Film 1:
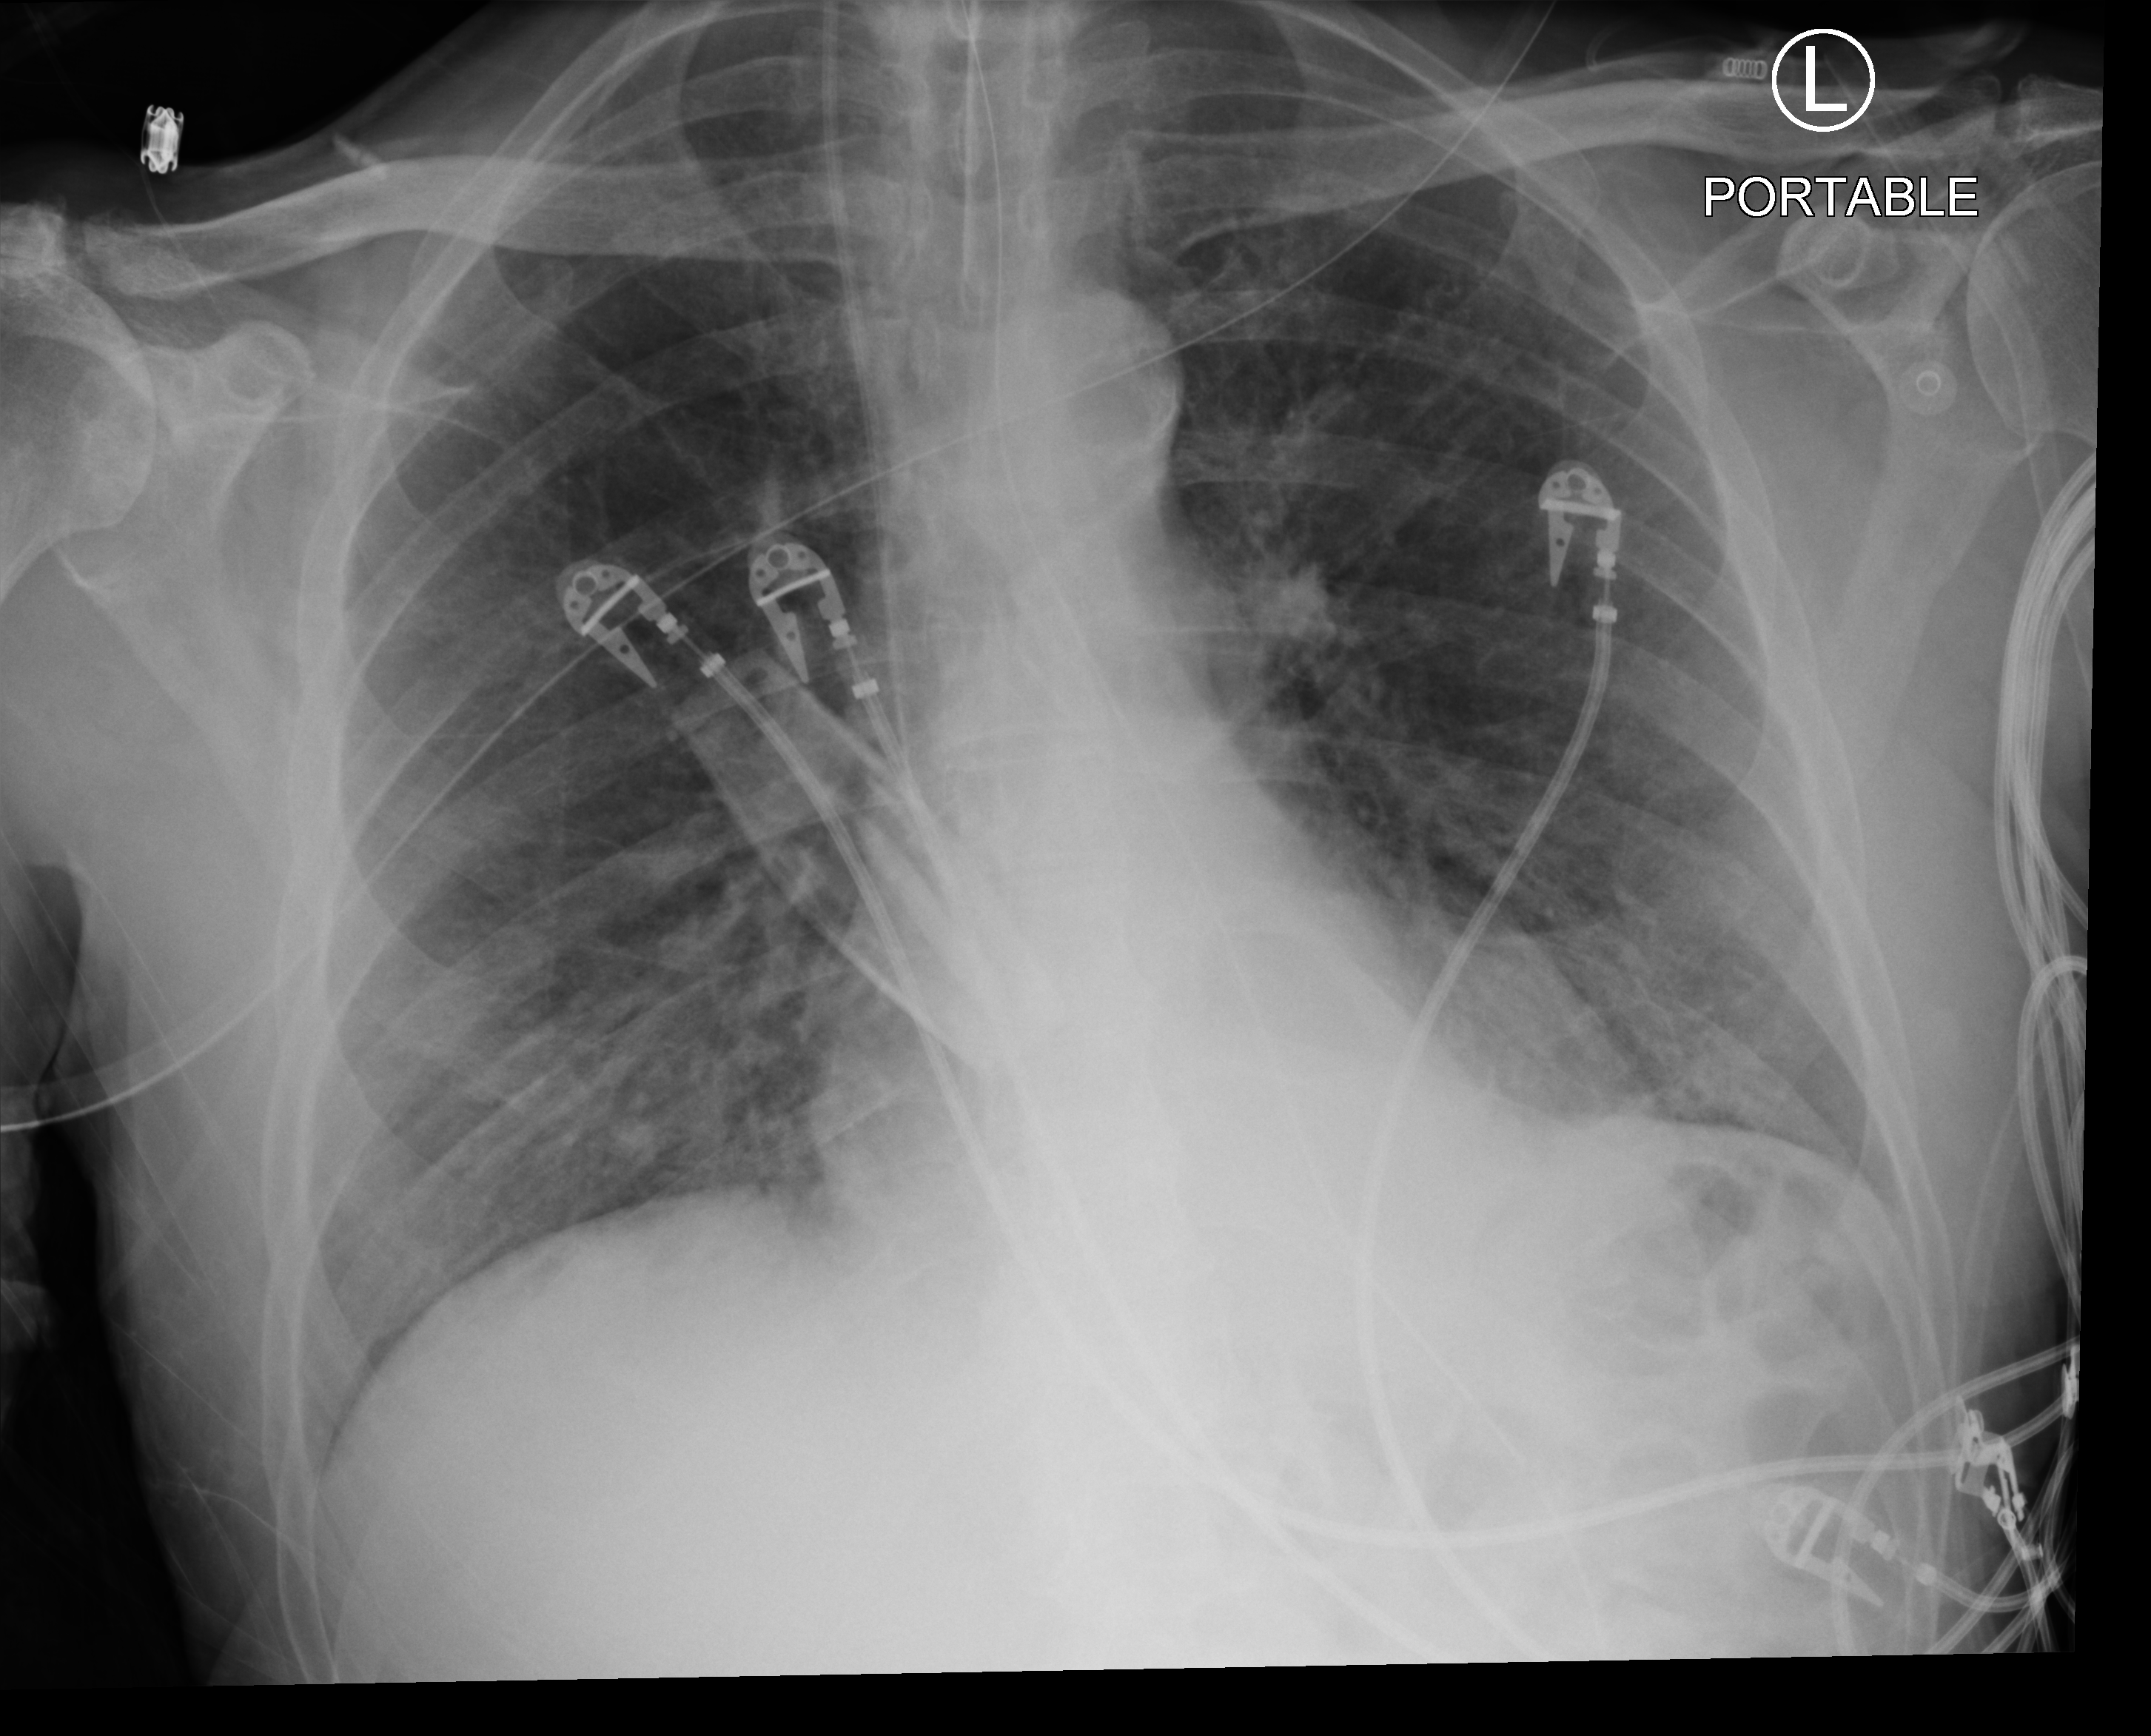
Chest X-ray, frontal view.
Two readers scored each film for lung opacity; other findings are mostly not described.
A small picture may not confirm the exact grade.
Right lung: mixed opacity, mostly ground-glass, involving 25–50%. Left lung: mixed opacity, mostly ground-glass, involving 25–50%.
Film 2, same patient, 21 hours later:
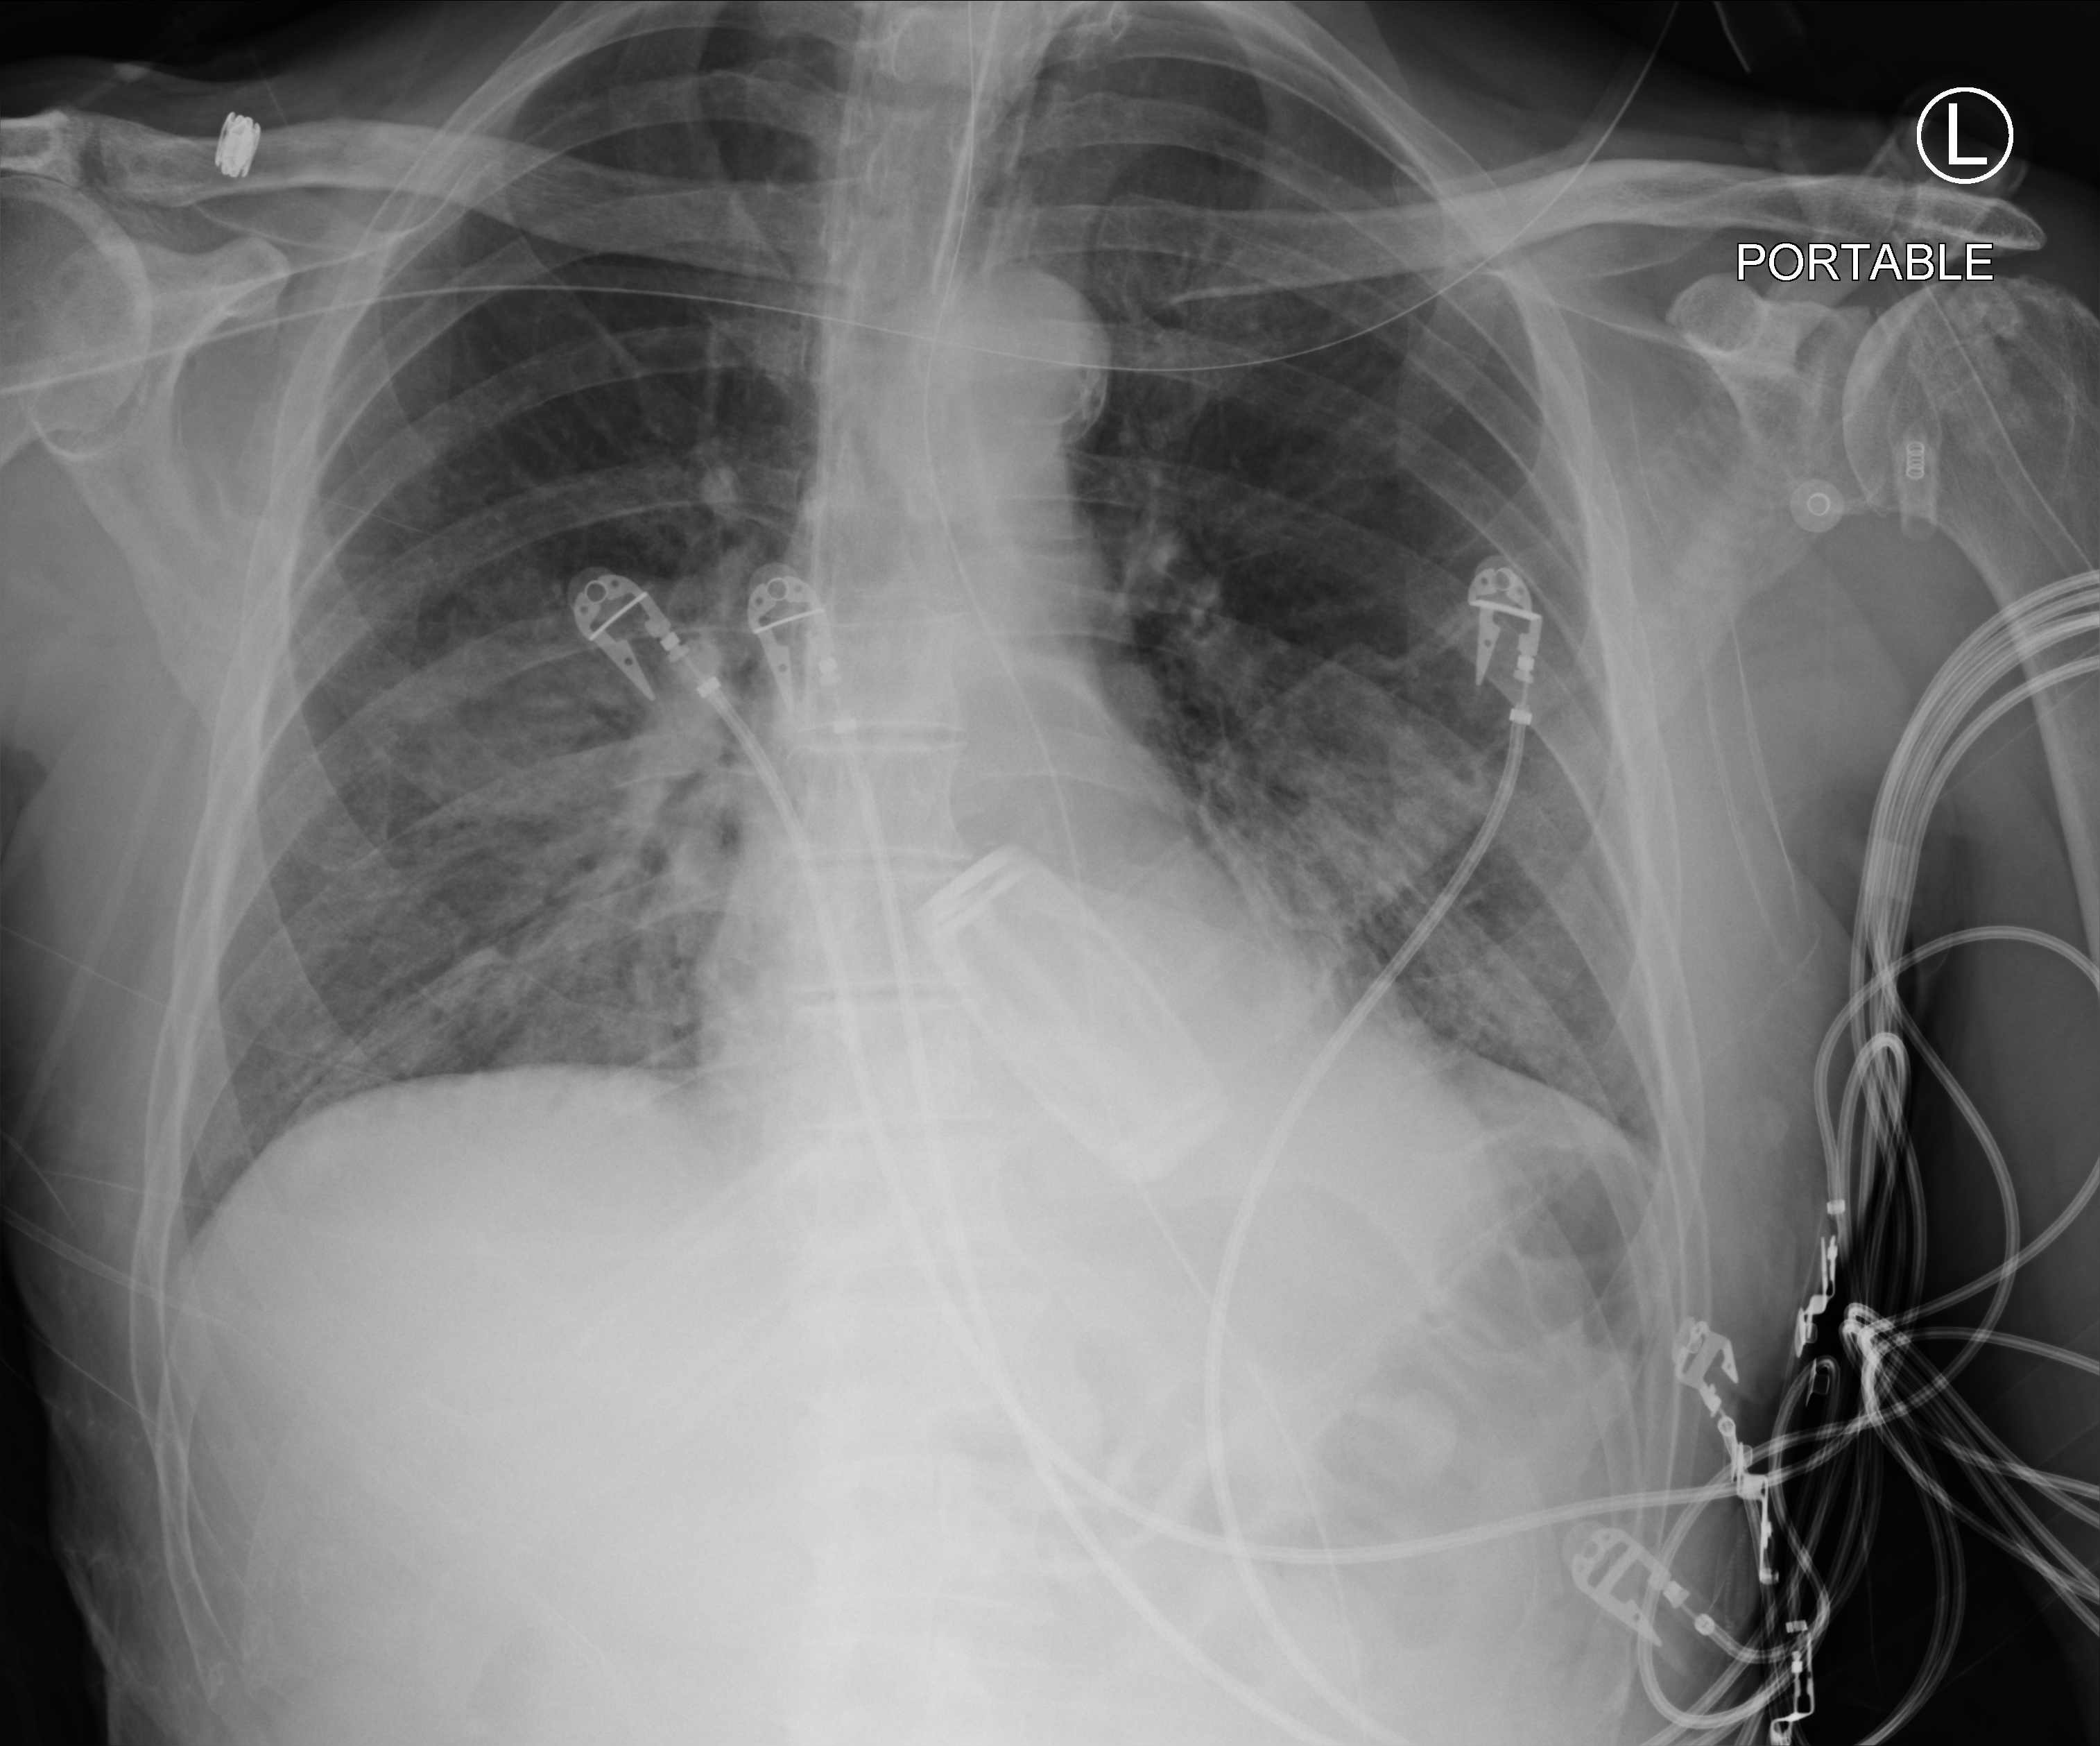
Right lung: mixed opacity, mostly ground-glass, involving 25–75% (readers differ). Left lung: mixed opacity, mostly ground-glass, involving 25–50%.
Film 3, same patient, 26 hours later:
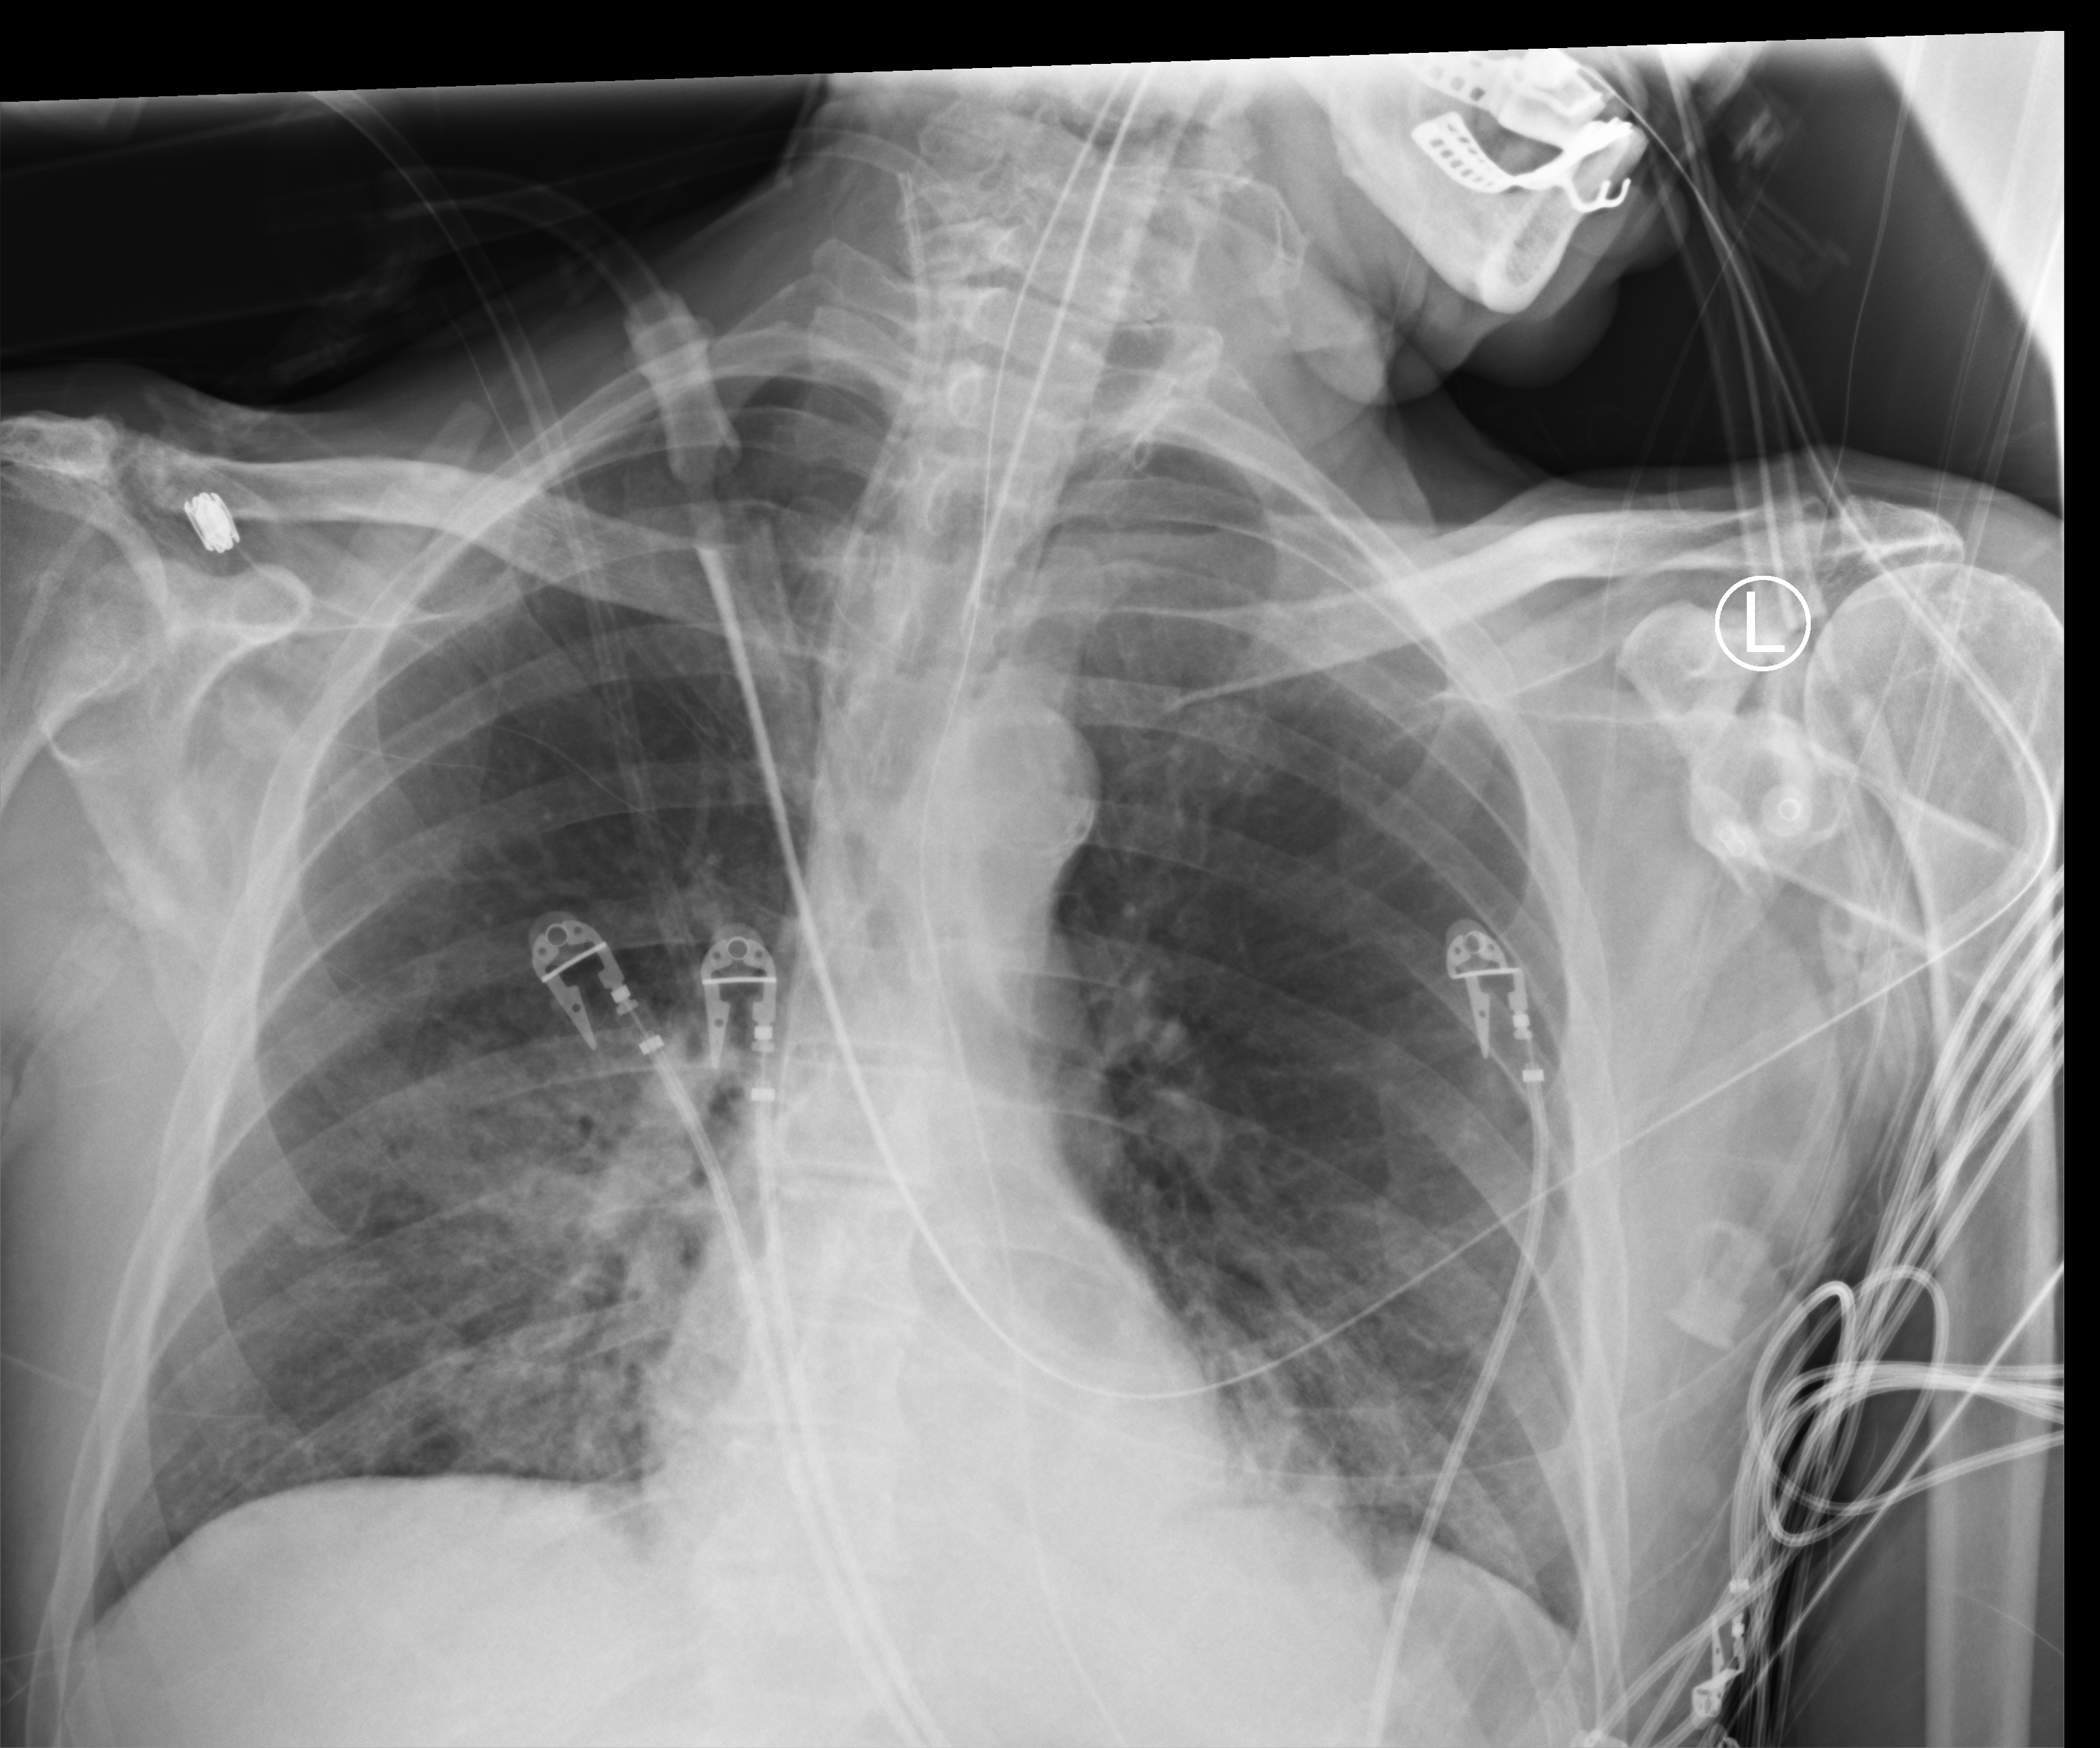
Right lung: mixed opacity, mostly ground-glass, involving 25–50%. Left lung: mixed opacity, mostly ground-glass, involving 25–50%.
Mean total extent is 4 of 8 on both the first and the last film.